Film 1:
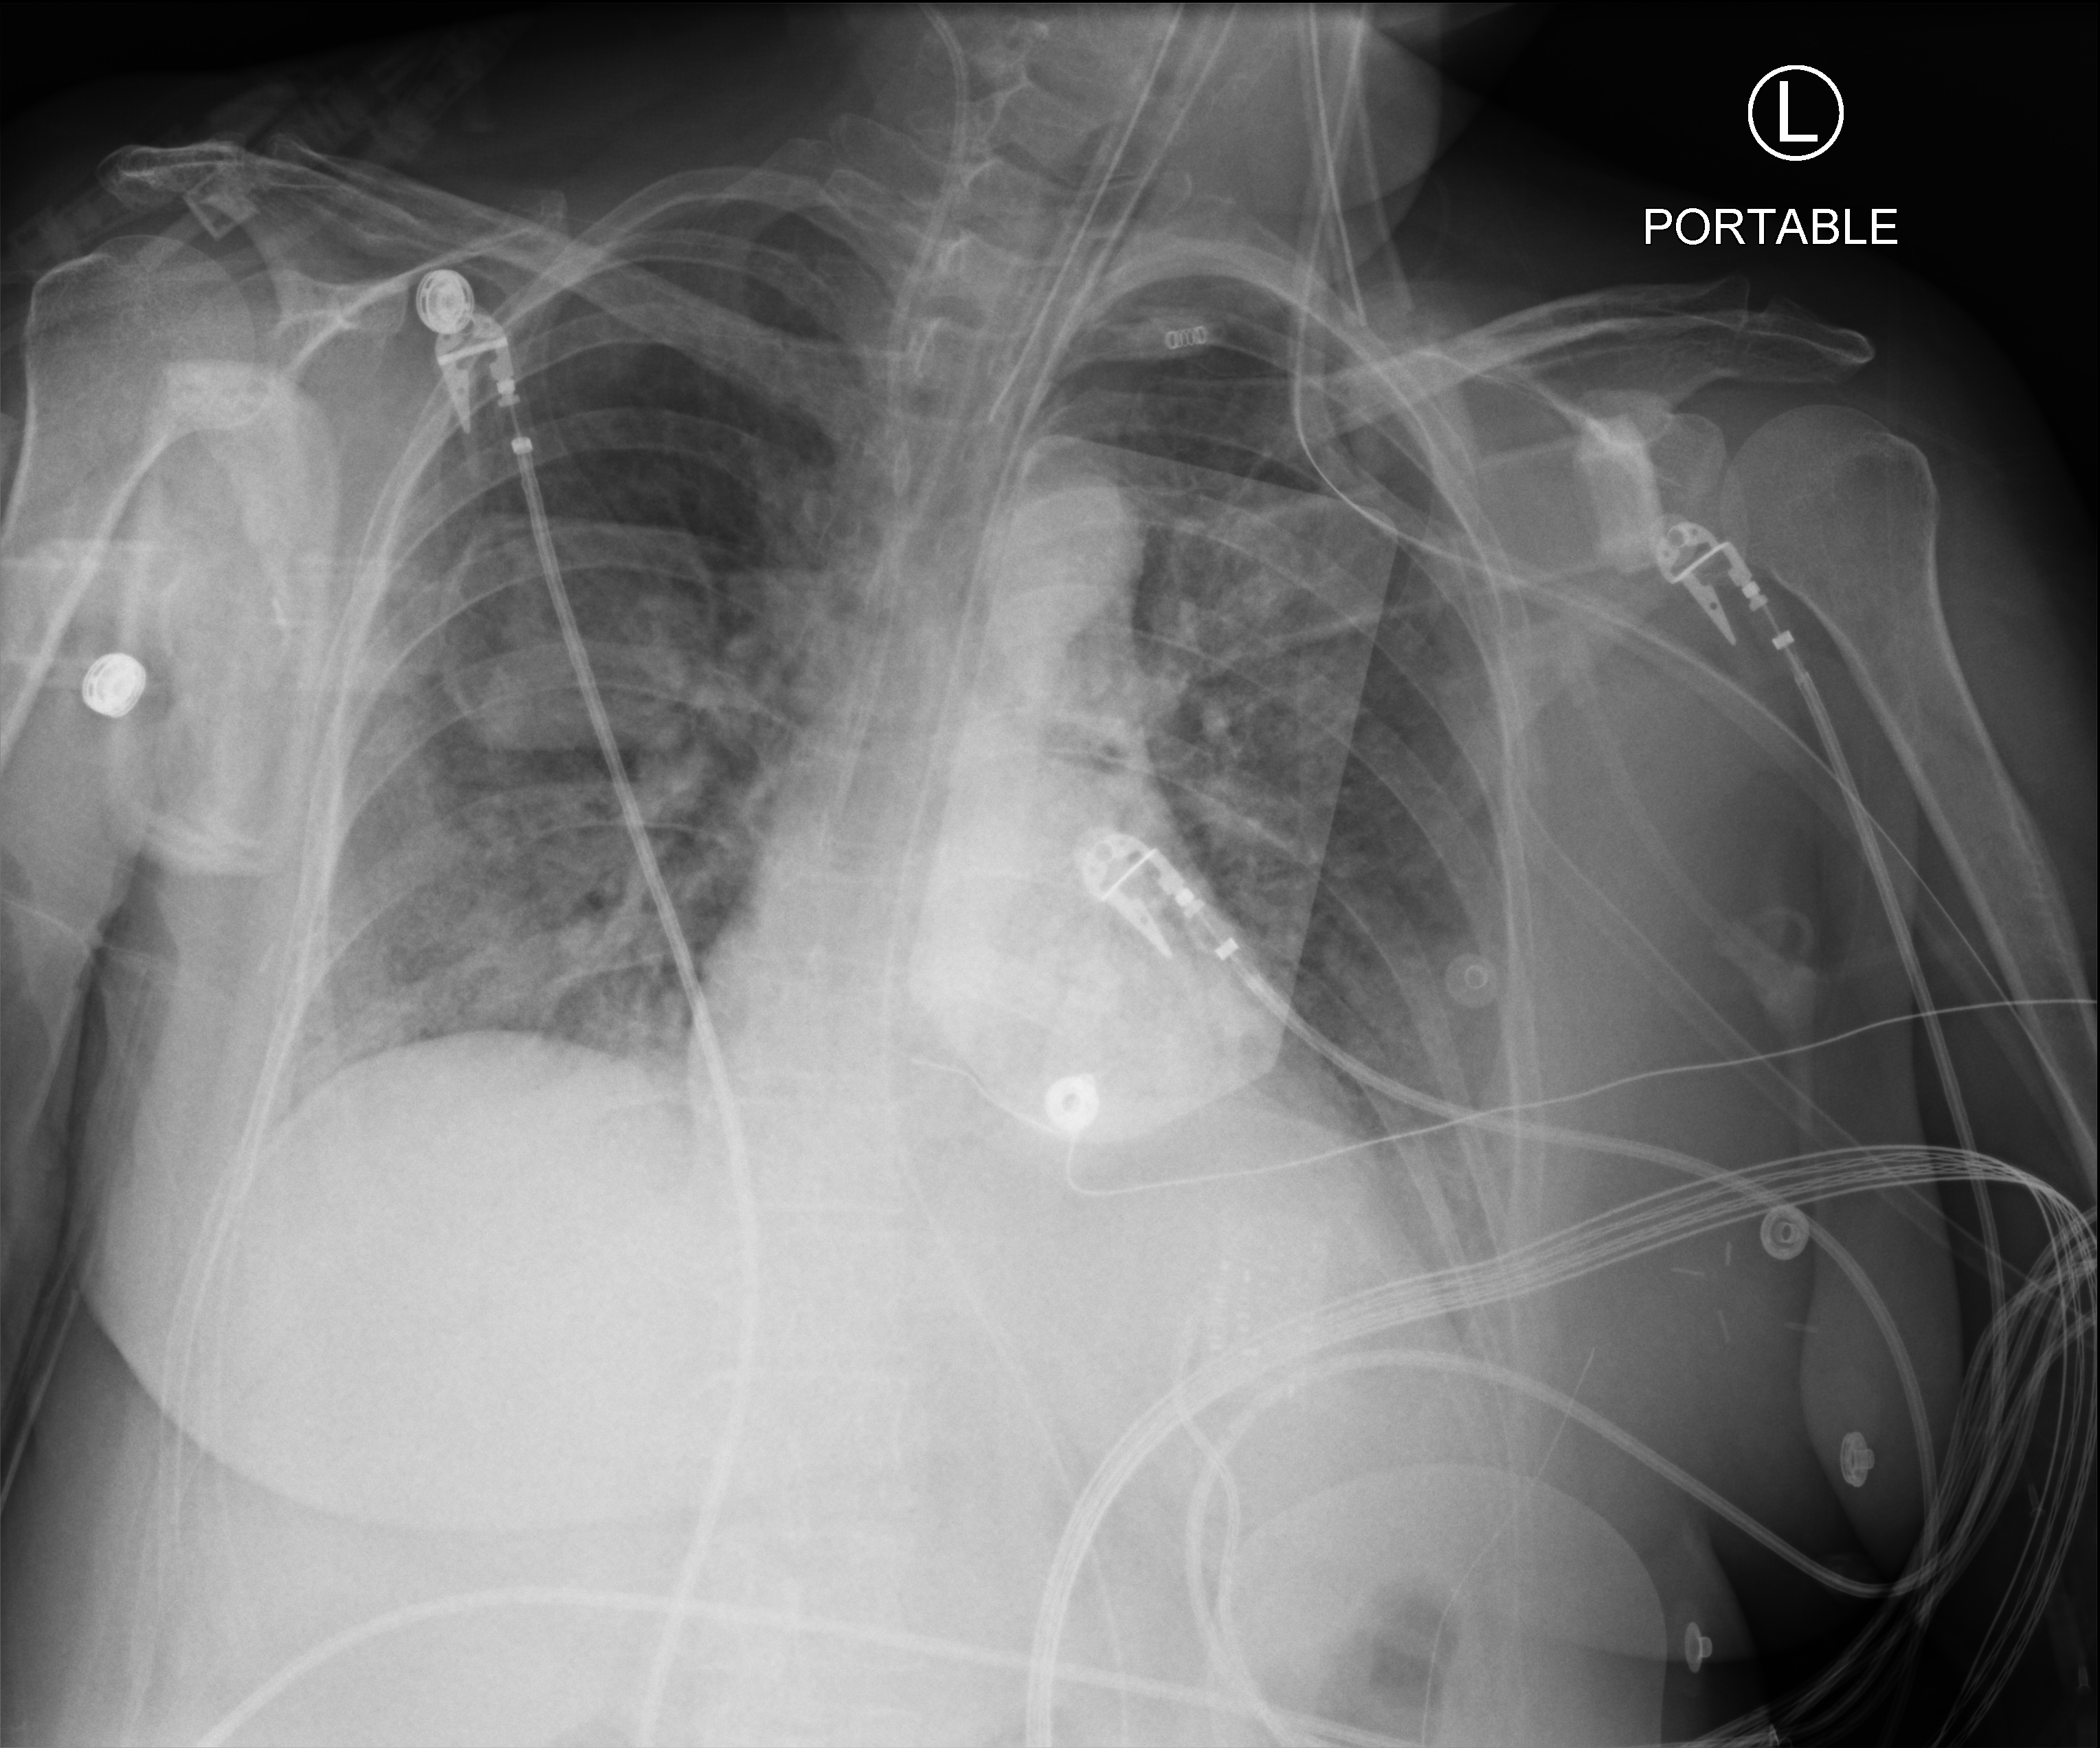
Frontal chest film.
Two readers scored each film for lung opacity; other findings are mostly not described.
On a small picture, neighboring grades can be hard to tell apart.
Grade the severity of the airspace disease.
Right lung: ground-glass opacity, involving 25–75% (readers differ). Left lung: ground-glass opacity, involving 25–50%.
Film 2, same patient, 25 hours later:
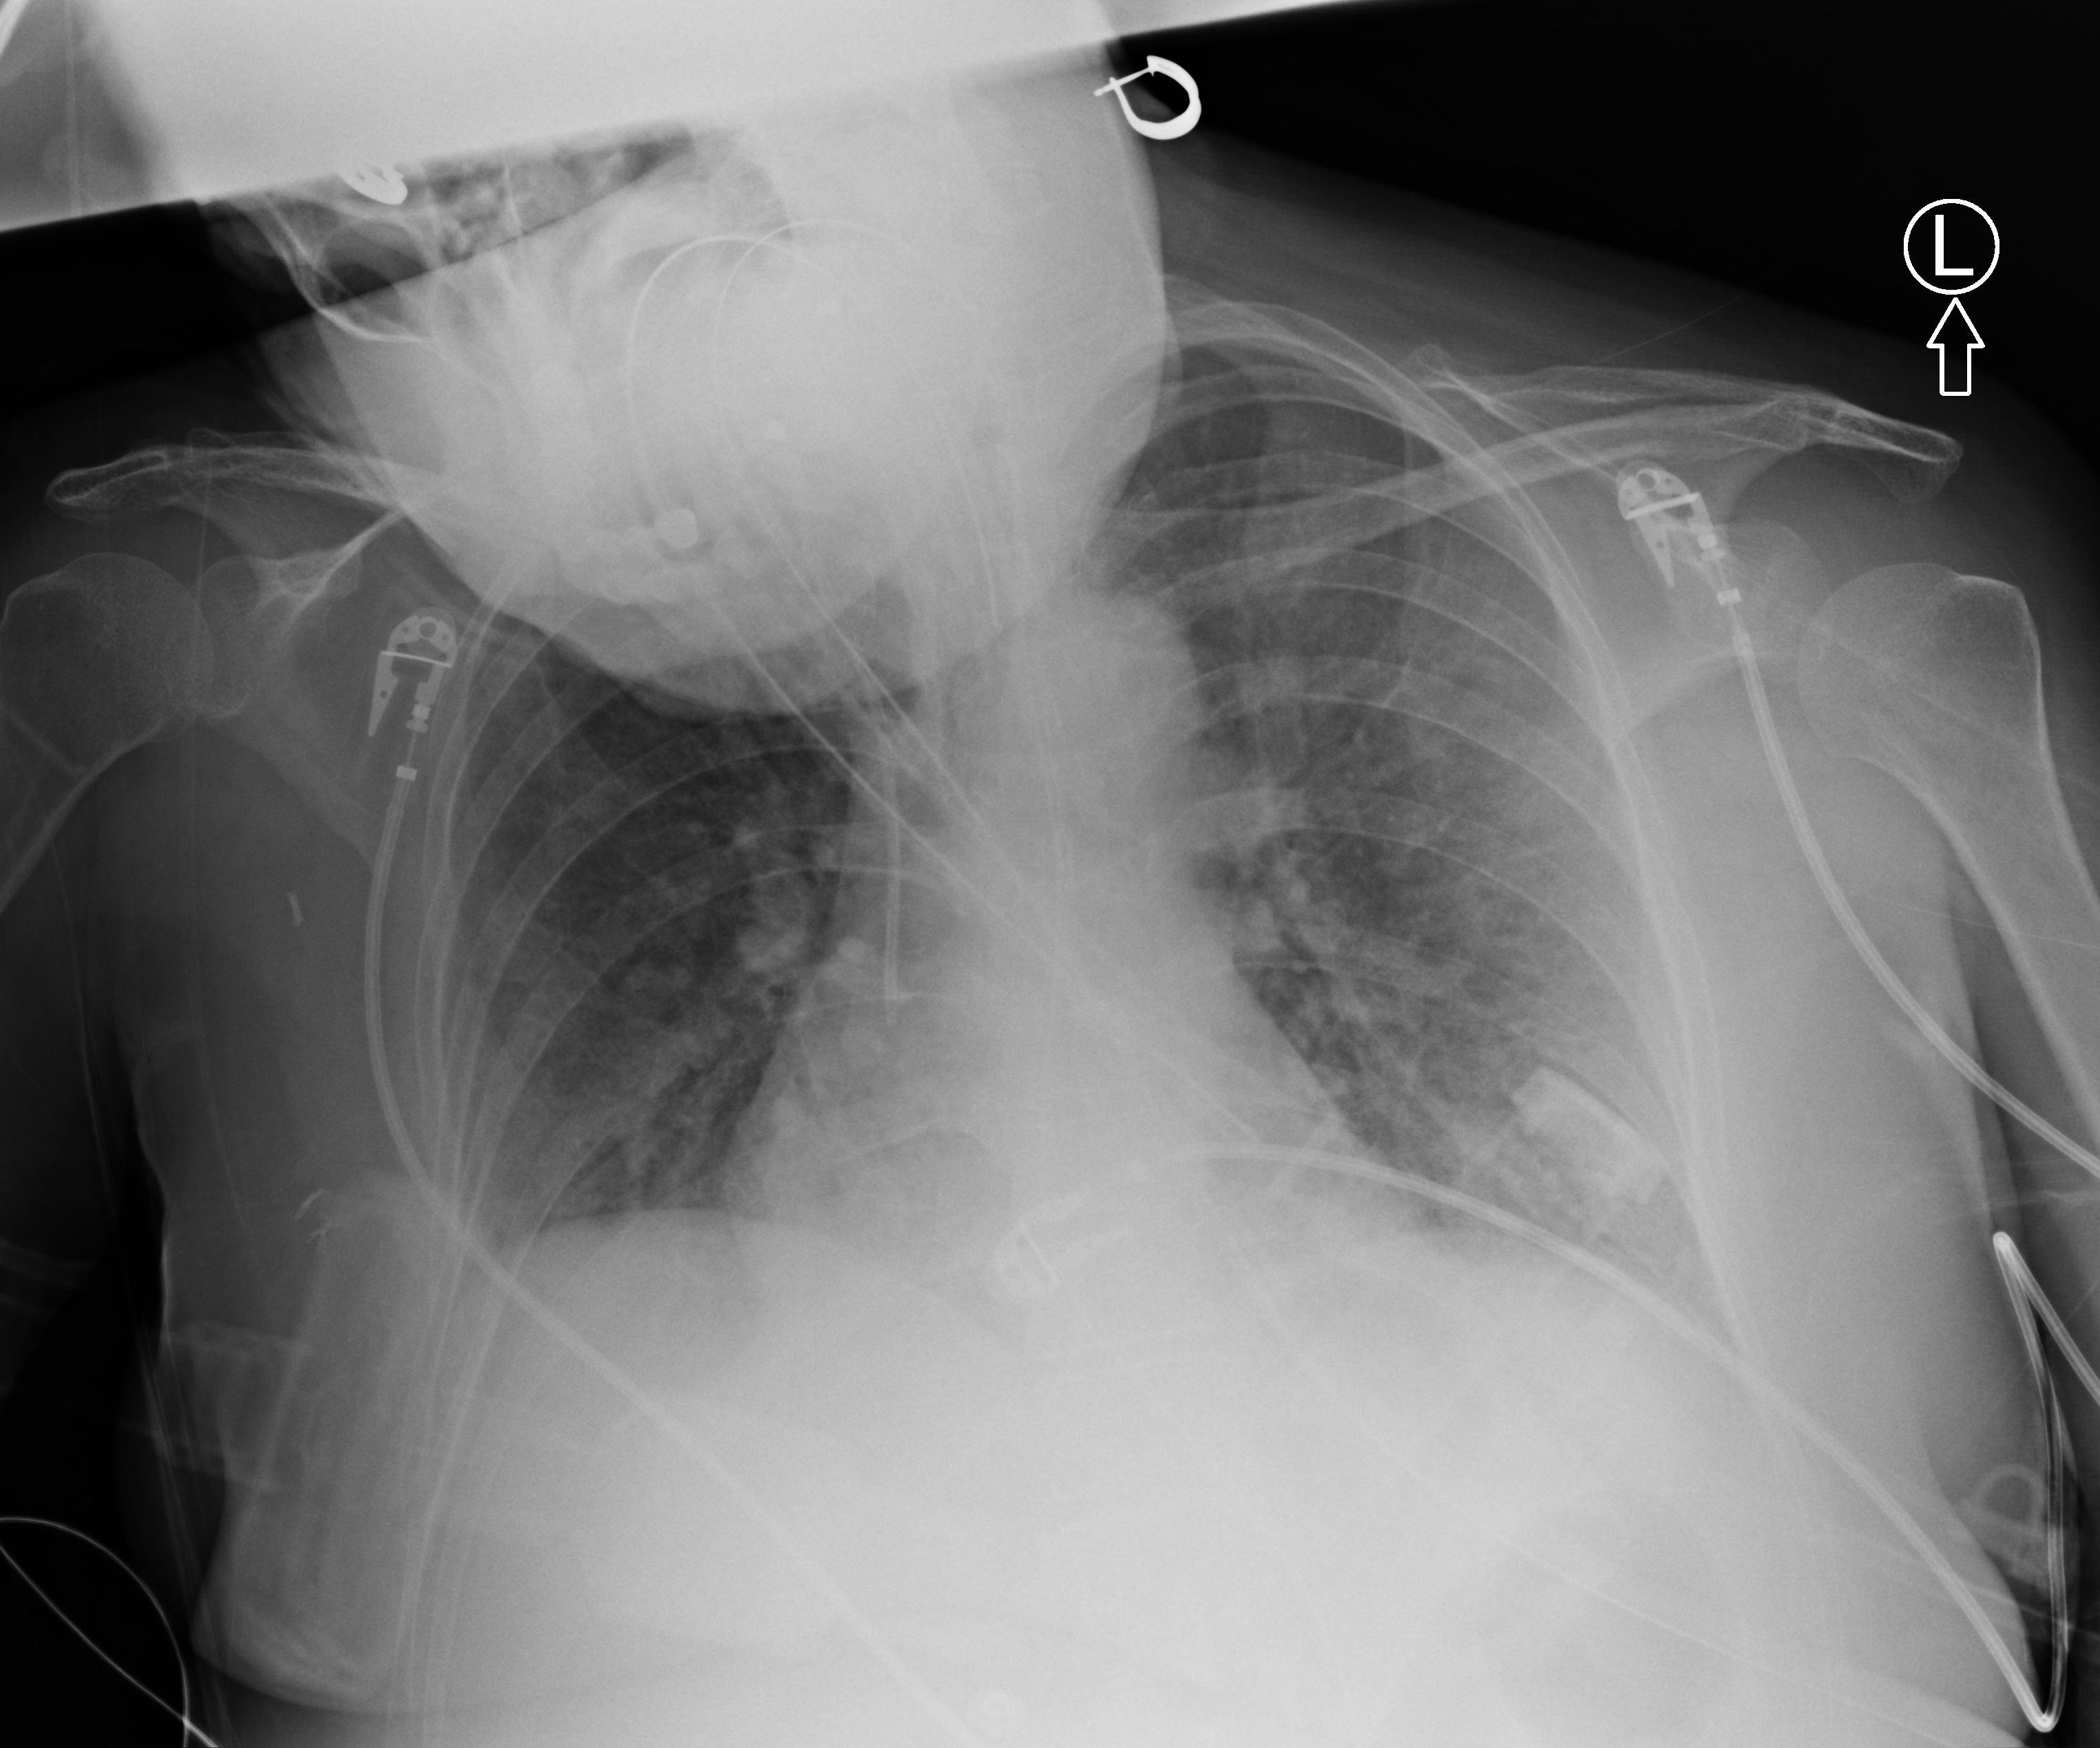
Right lung: ground-glass opacity, involving 25–50%. Left lung: ground-glass opacity, involving 51–75%.
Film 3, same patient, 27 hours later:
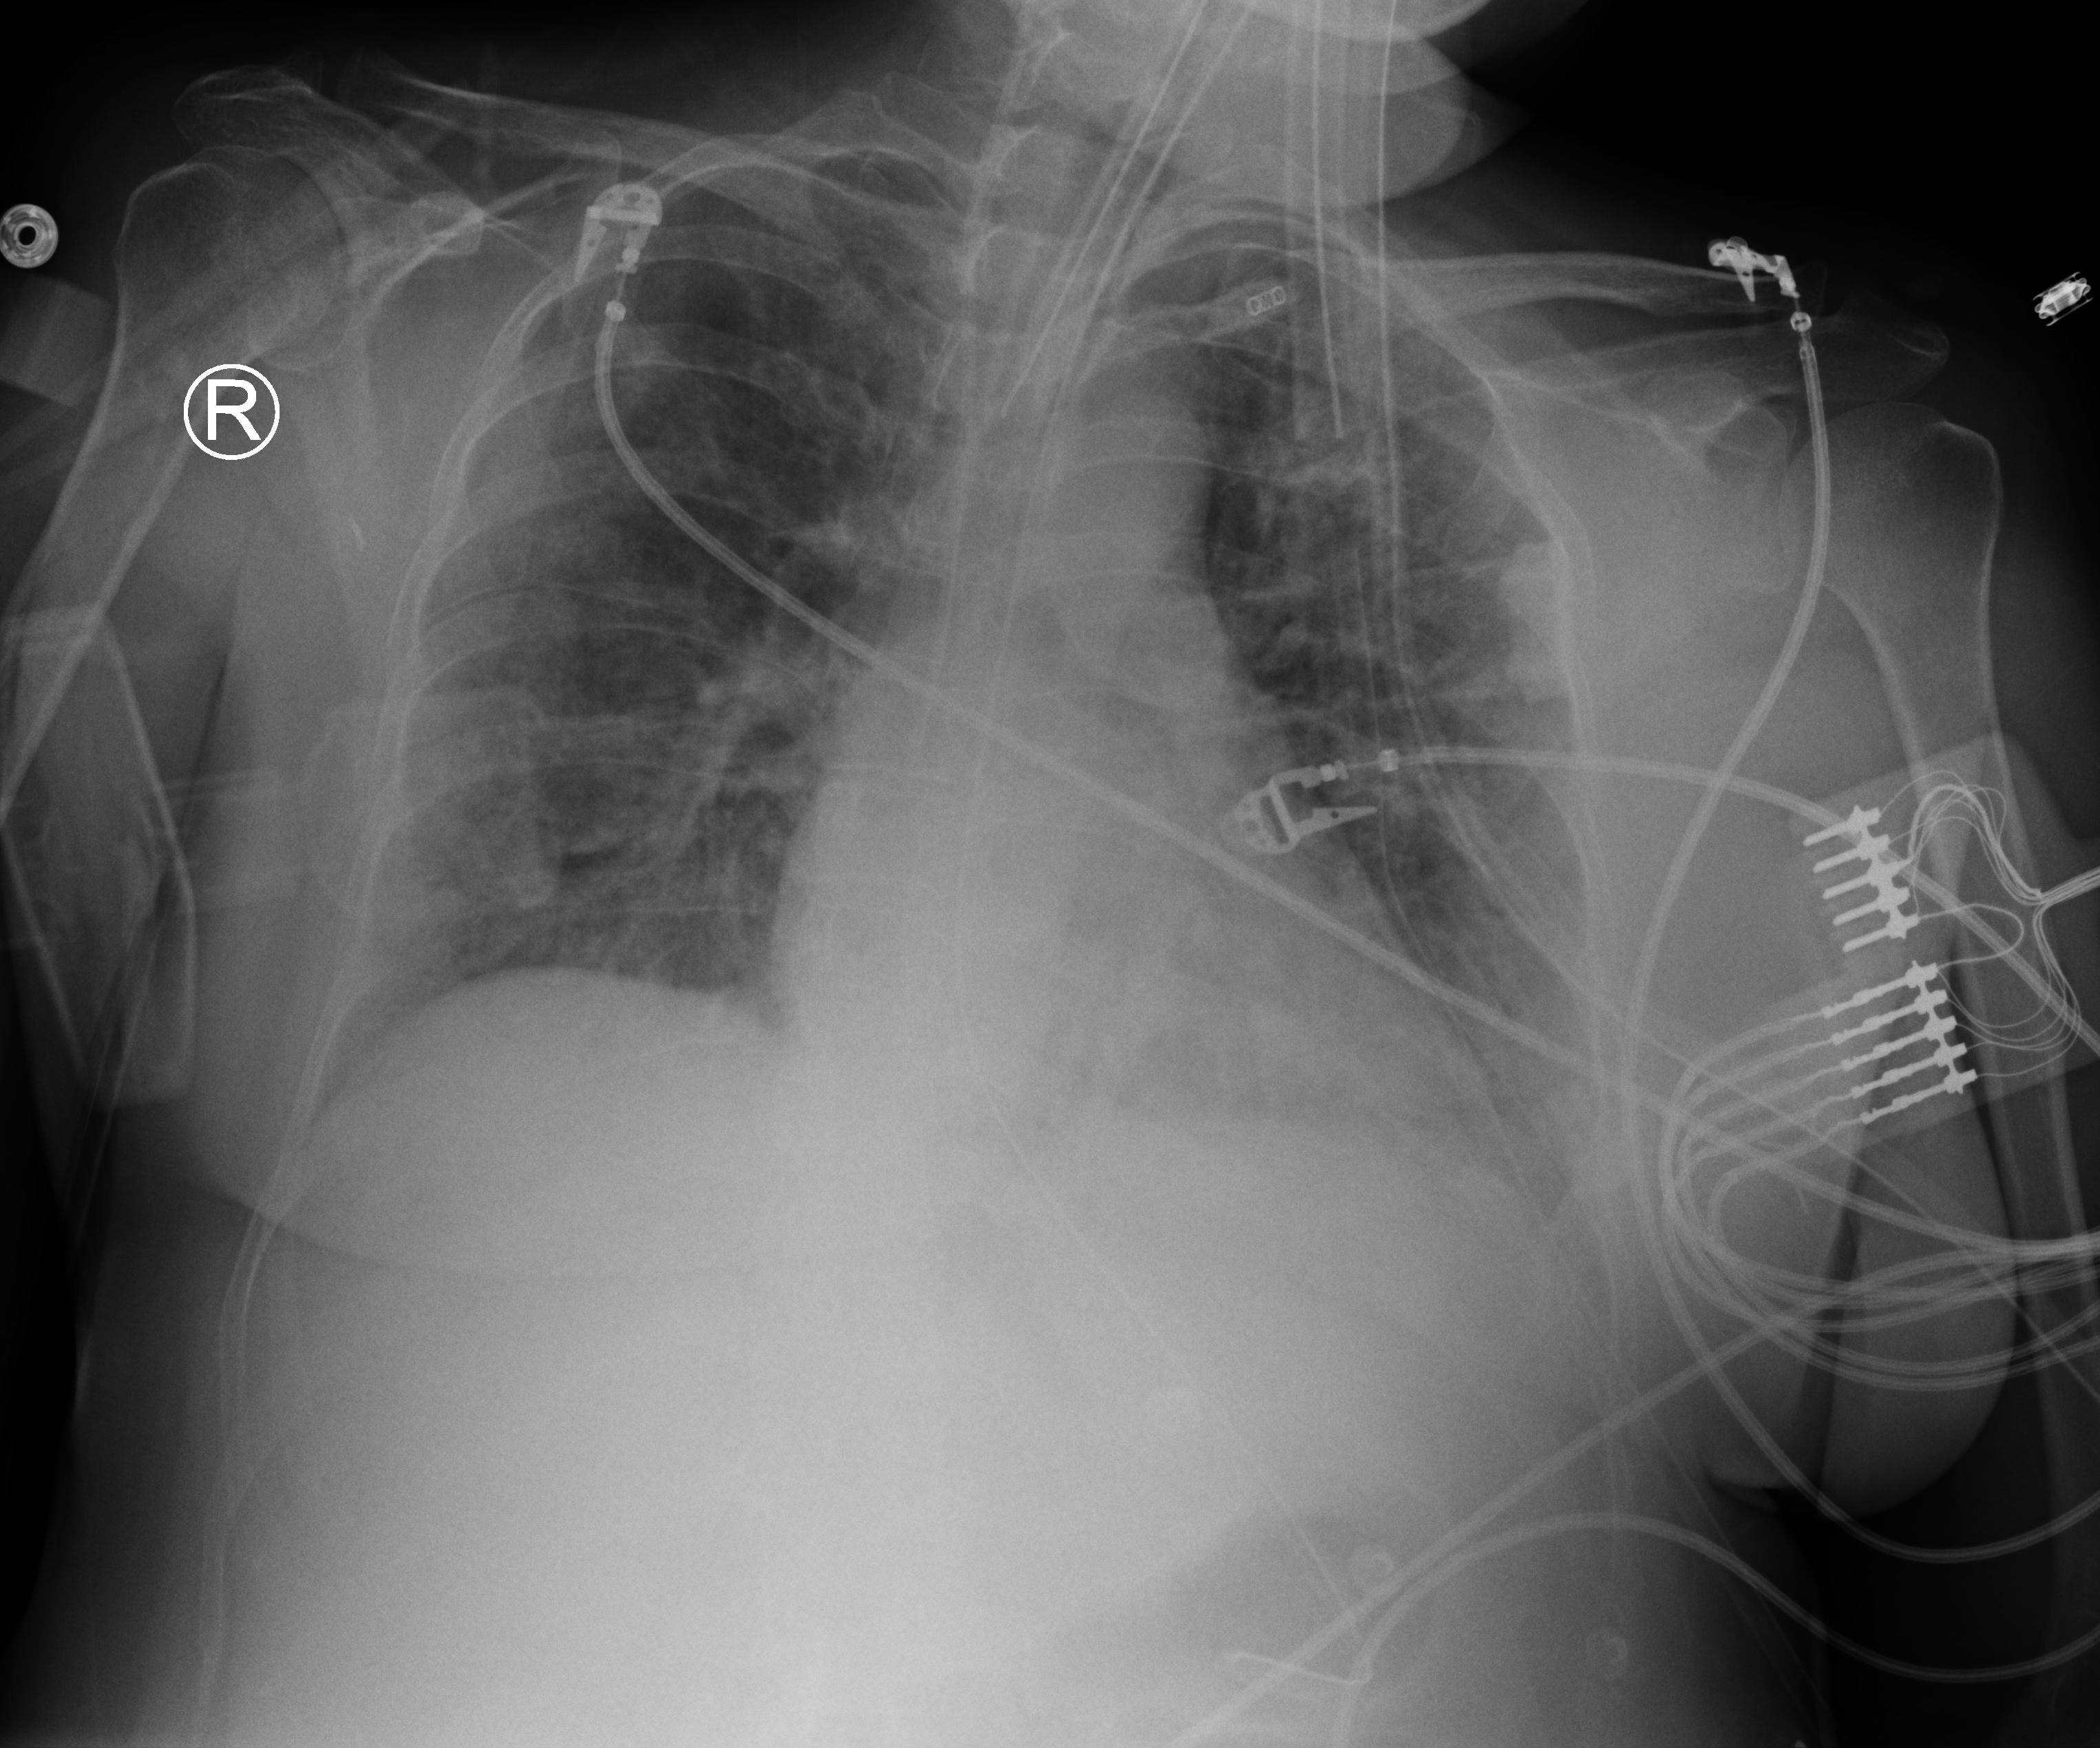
Right lung: ground-glass opacity, involving 25–75% (readers differ). Left lung: ground-glass opacity, involving up to 50% (readers differ).
Mean total extent fell from 4.5 of 8 on the first film to 4 on the last.